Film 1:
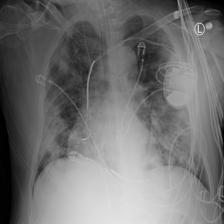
Chest X-ray, frontal view.
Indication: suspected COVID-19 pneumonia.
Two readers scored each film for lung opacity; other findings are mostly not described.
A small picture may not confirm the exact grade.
Right lung: mixed opacity, mostly consolidation, involving 51–75%. Left lung: mixed opacity, mostly consolidation, involving 51–100% (readers differ).
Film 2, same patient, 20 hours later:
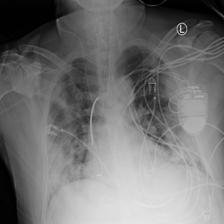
Right lung: mixed opacity, mostly consolidation, involving 51–100% (readers differ). Left lung: mixed opacity, mostly consolidation, involving 51–75%.
The first and last films have the same mean total extent, 6.5 of 8.